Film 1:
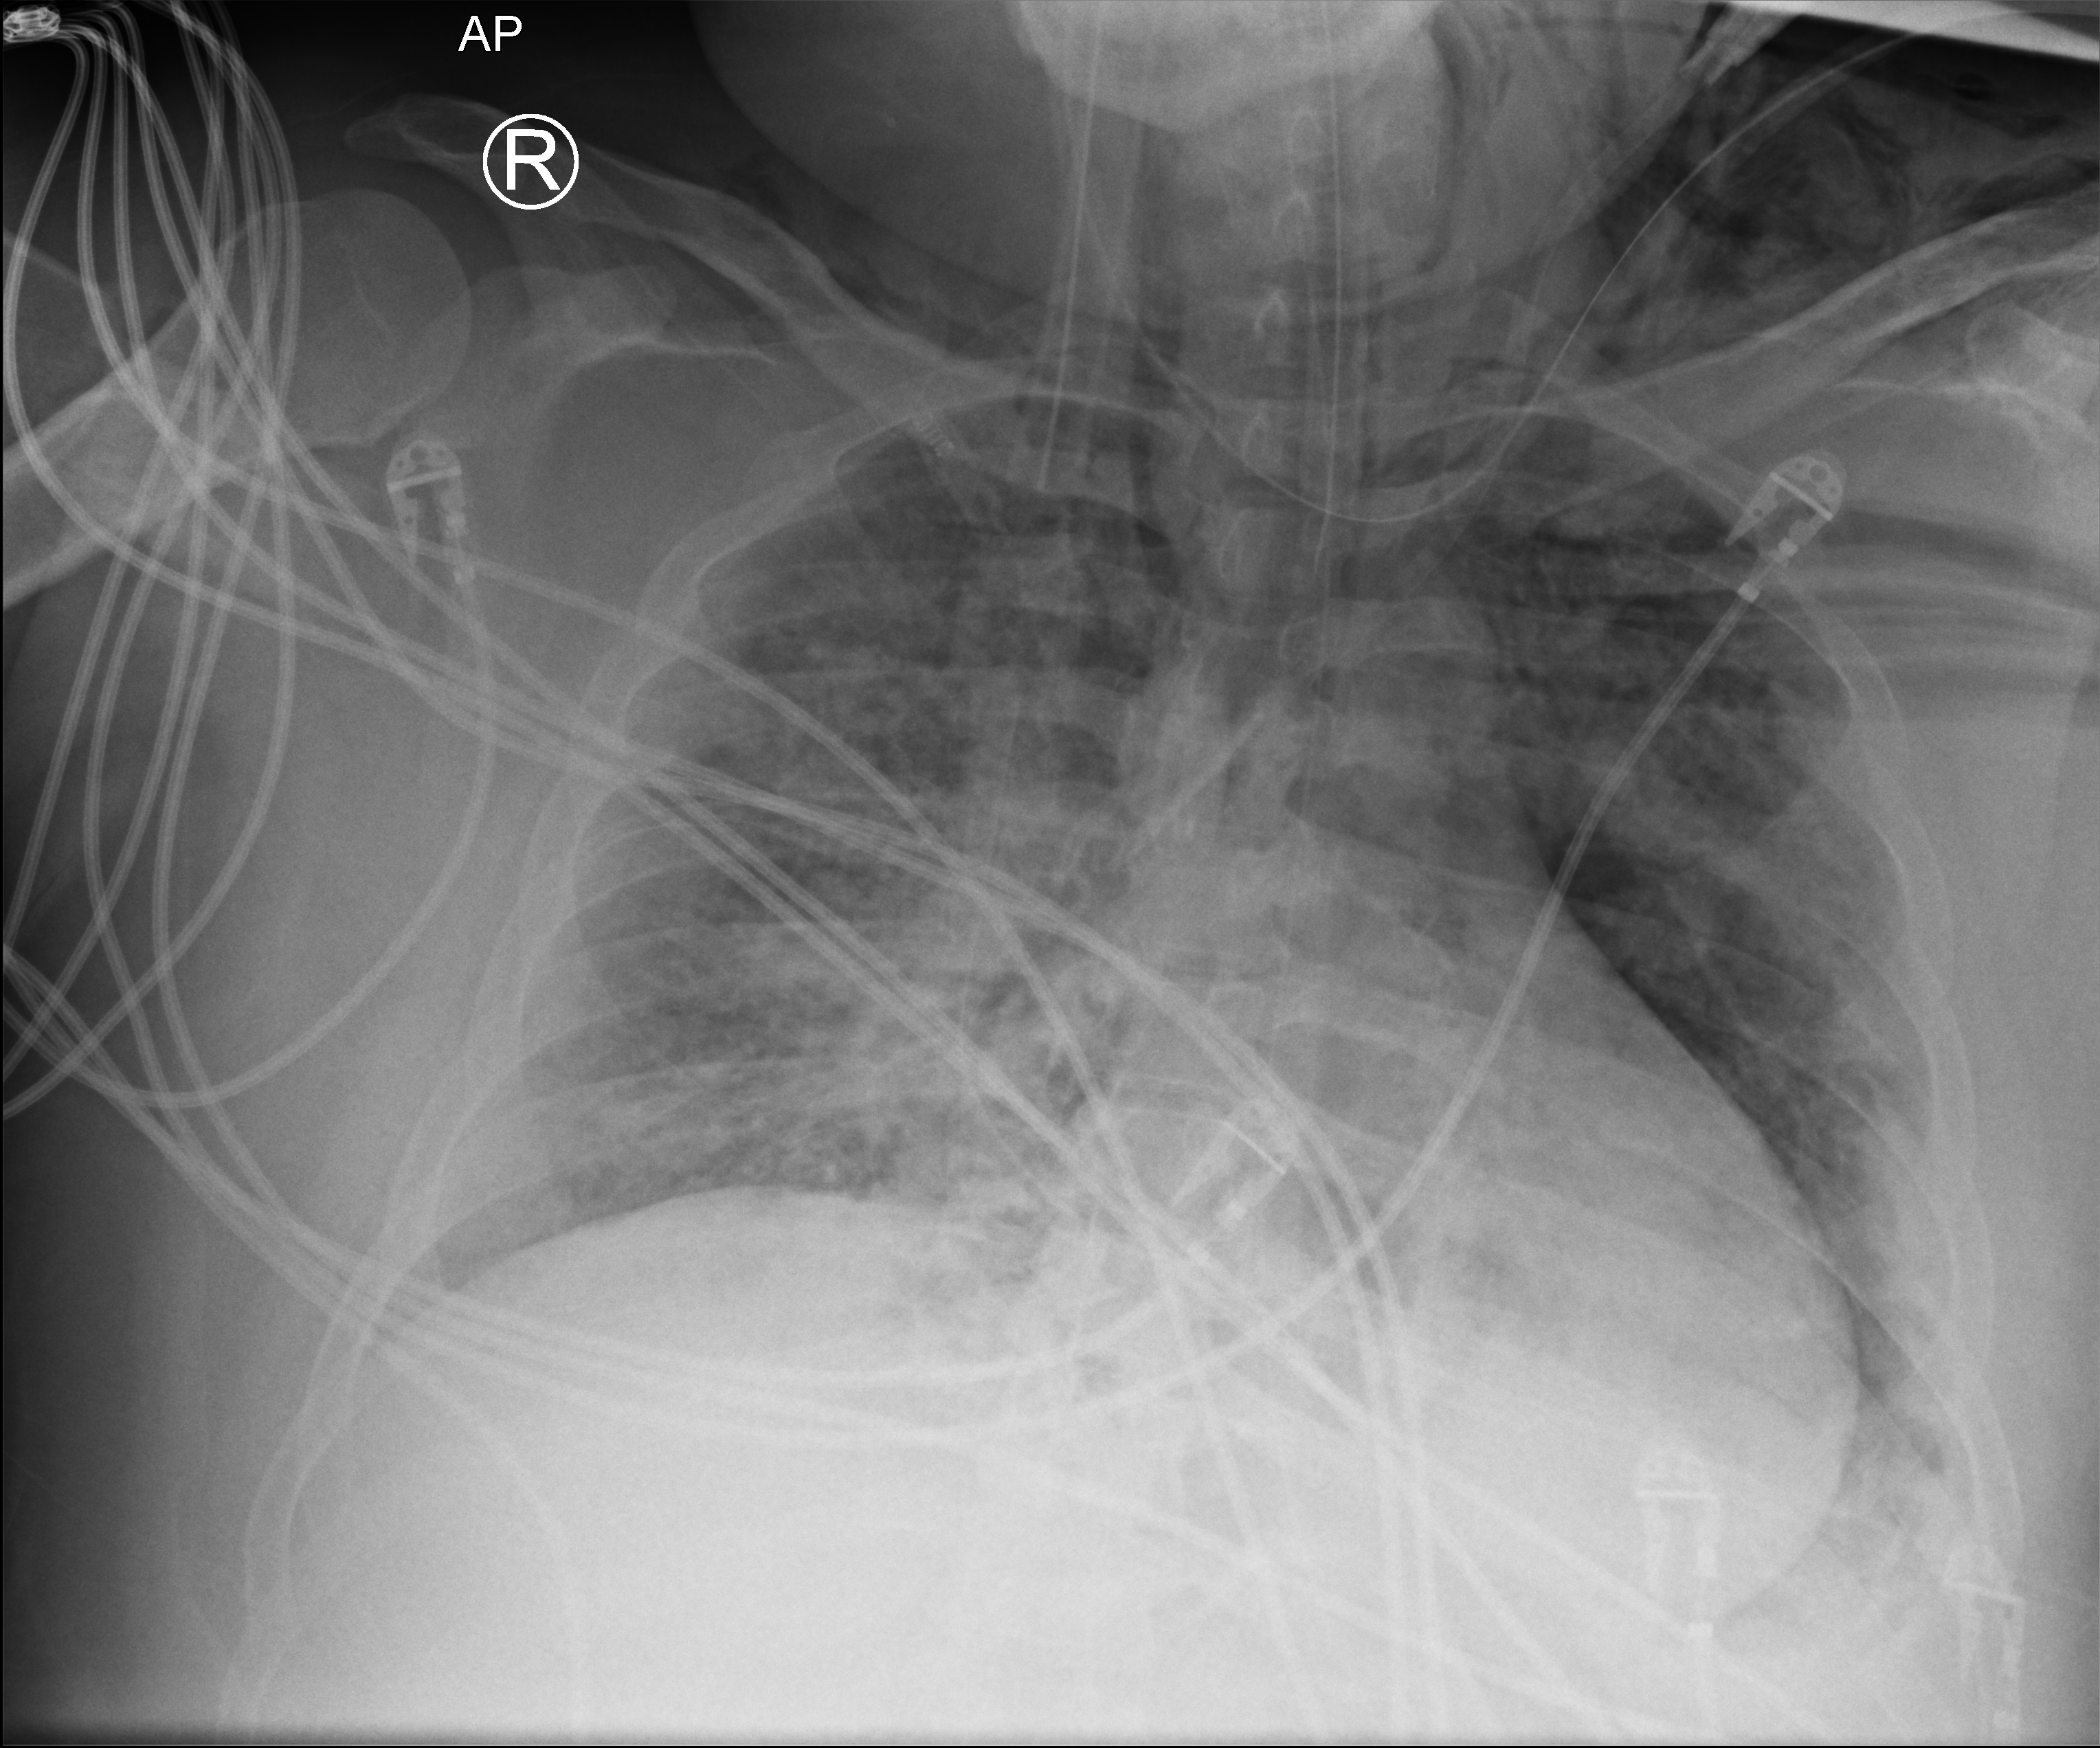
Frontal chest radiograph.
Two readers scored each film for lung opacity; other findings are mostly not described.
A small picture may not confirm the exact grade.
Right lung: mixed opacity, mostly ground-glass, involving over 75%. Left lung: one reader saw mixed opacity, mostly ground-glass, involving over 75%; the other saw ground-glass opacity, involving over 75%.
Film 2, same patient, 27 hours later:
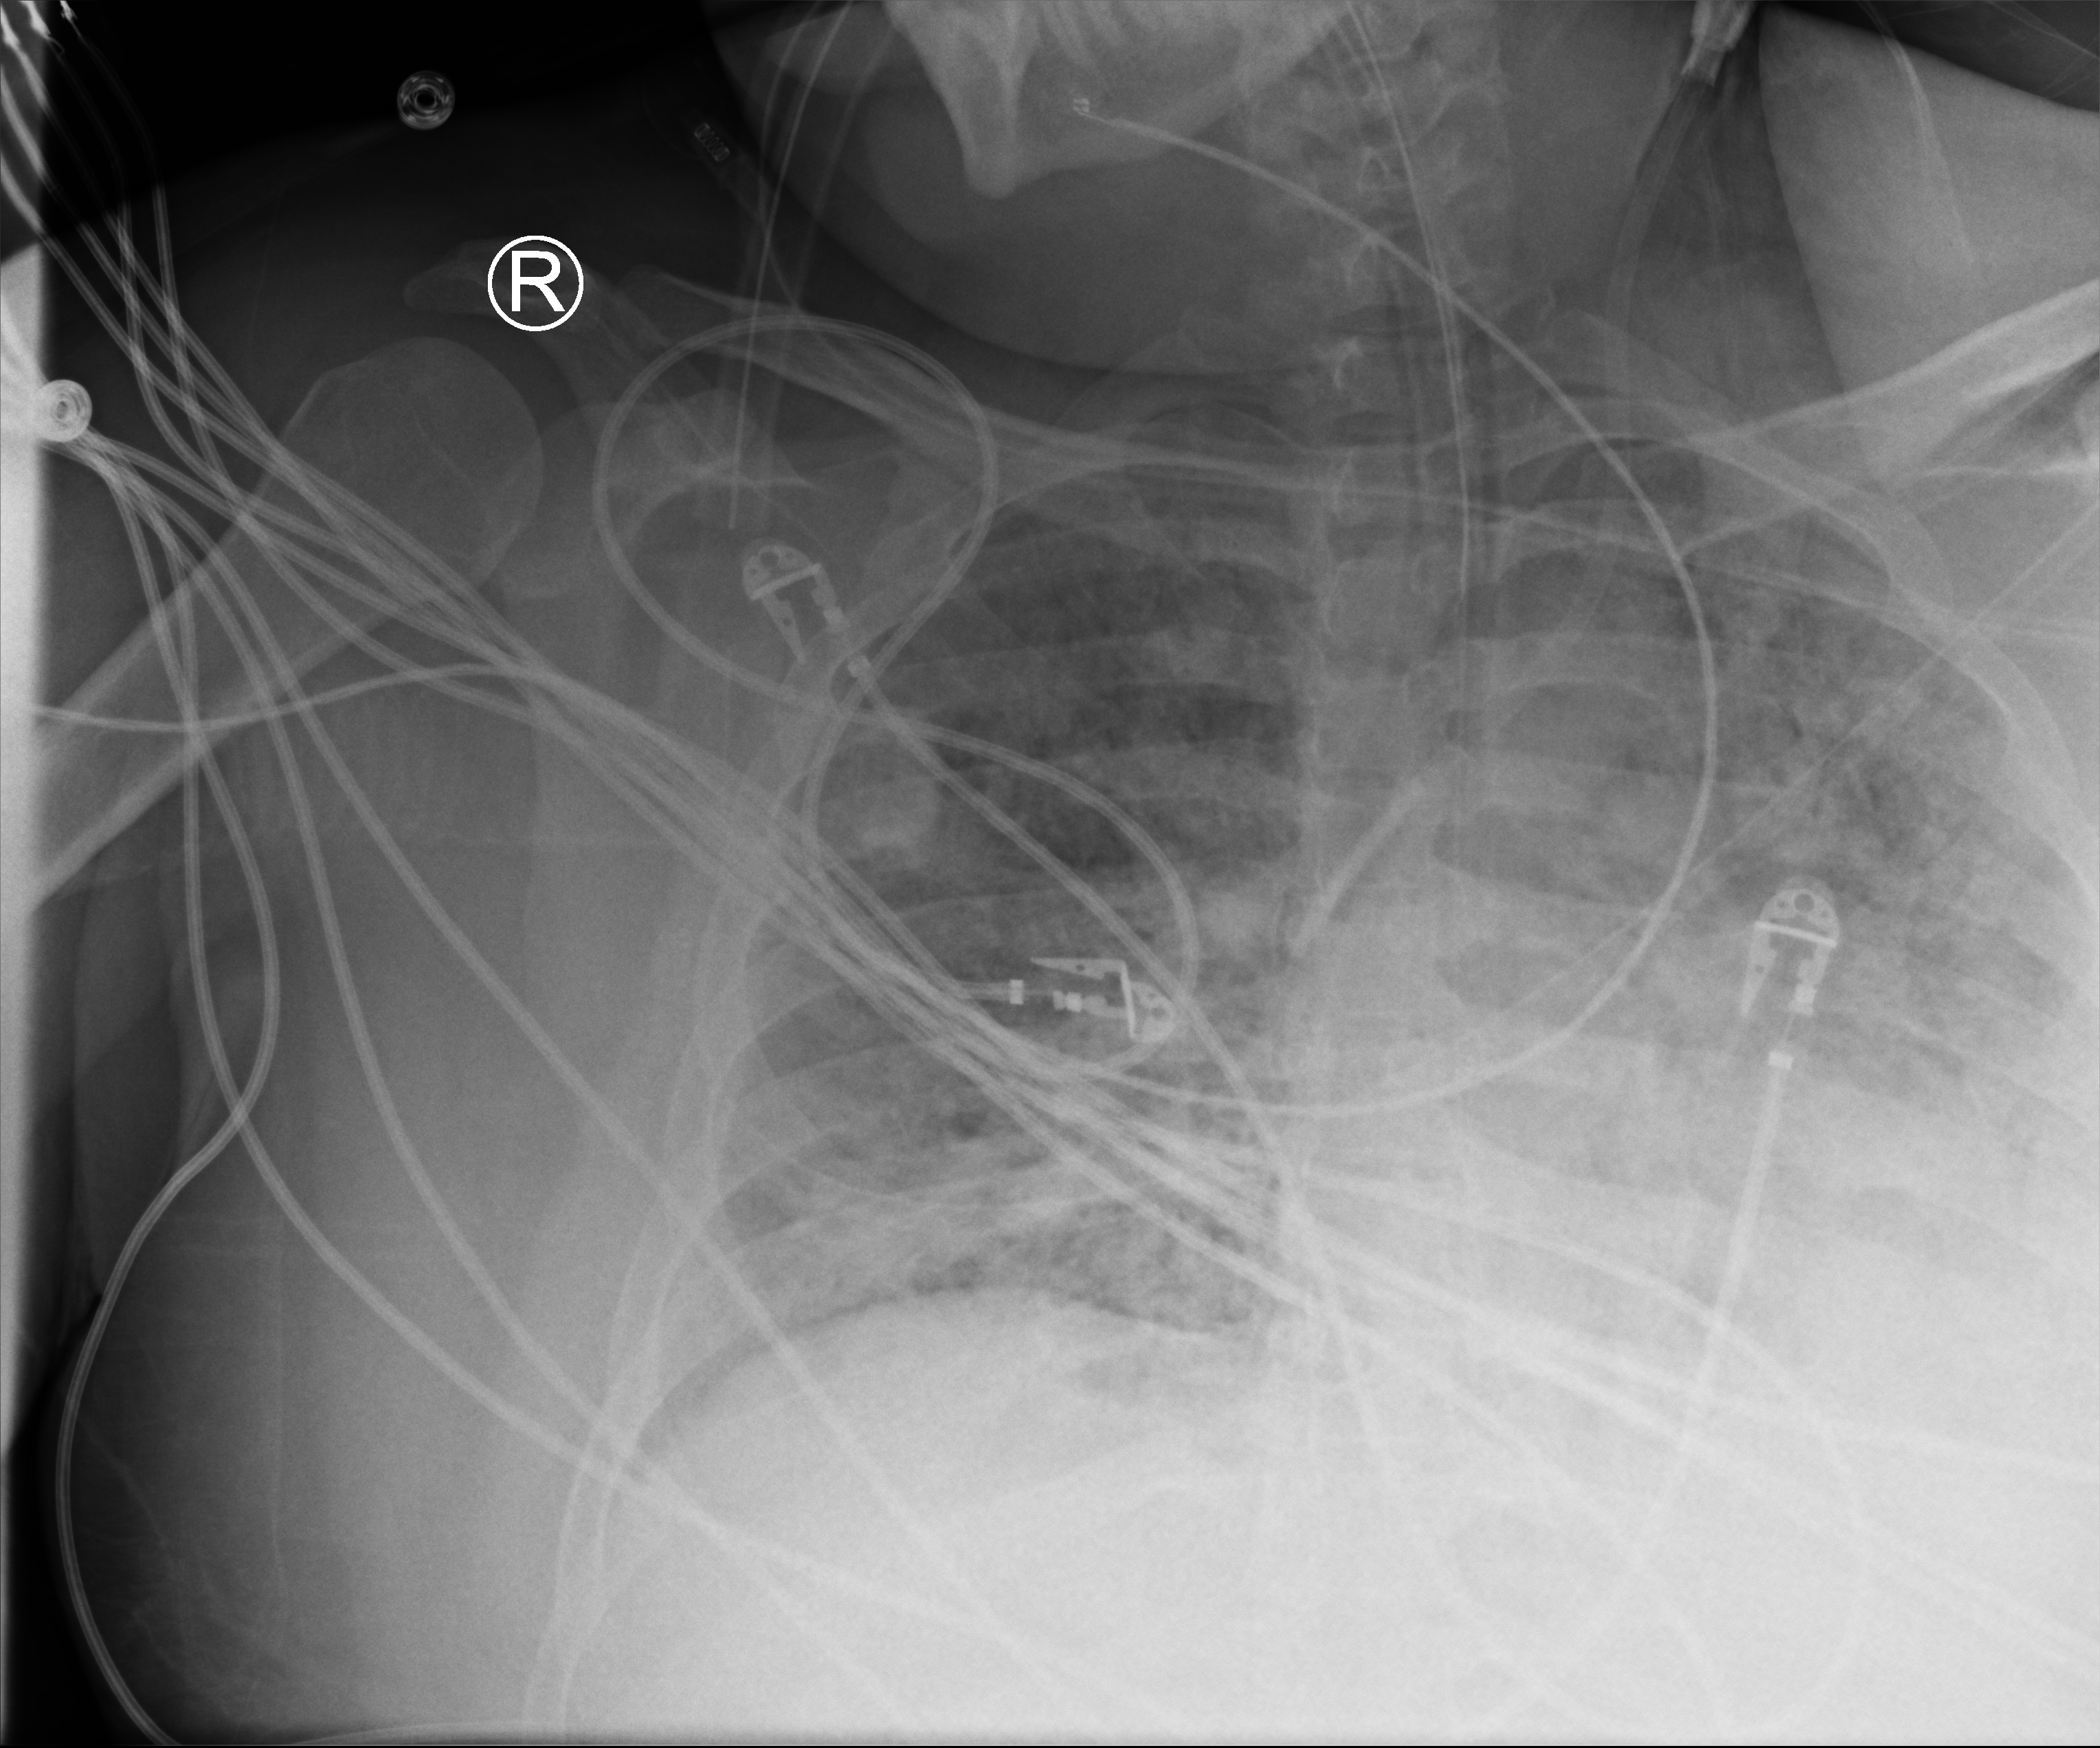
Right lung: mixed opacity, mostly ground-glass, involving over 75%. Left lung: mixed opacity, mostly consolidation, involving over 75%.
The first and last films have the same mean total extent, 8 of 8.